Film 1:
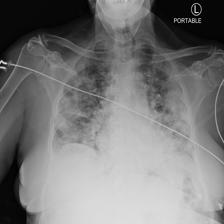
Frontal chest film.
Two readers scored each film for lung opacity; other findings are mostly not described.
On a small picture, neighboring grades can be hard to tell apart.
Right lung: one reader saw mixed opacity, mostly consolidation, involving over 75%; the other saw mixed opacity, mostly ground-glass, involving over 75%. Left lung: one reader saw mixed opacity, mostly consolidation, involving over 75%; the other saw mixed opacity, mostly ground-glass, involving over 75%.
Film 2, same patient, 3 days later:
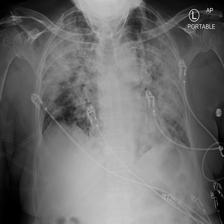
Right lung: mixed opacity, mostly consolidation, involving over 75%. Left lung: mixed opacity, mostly consolidation, involving over 75%.
Mean total extent is 8 of 8 on both the first and the last film.